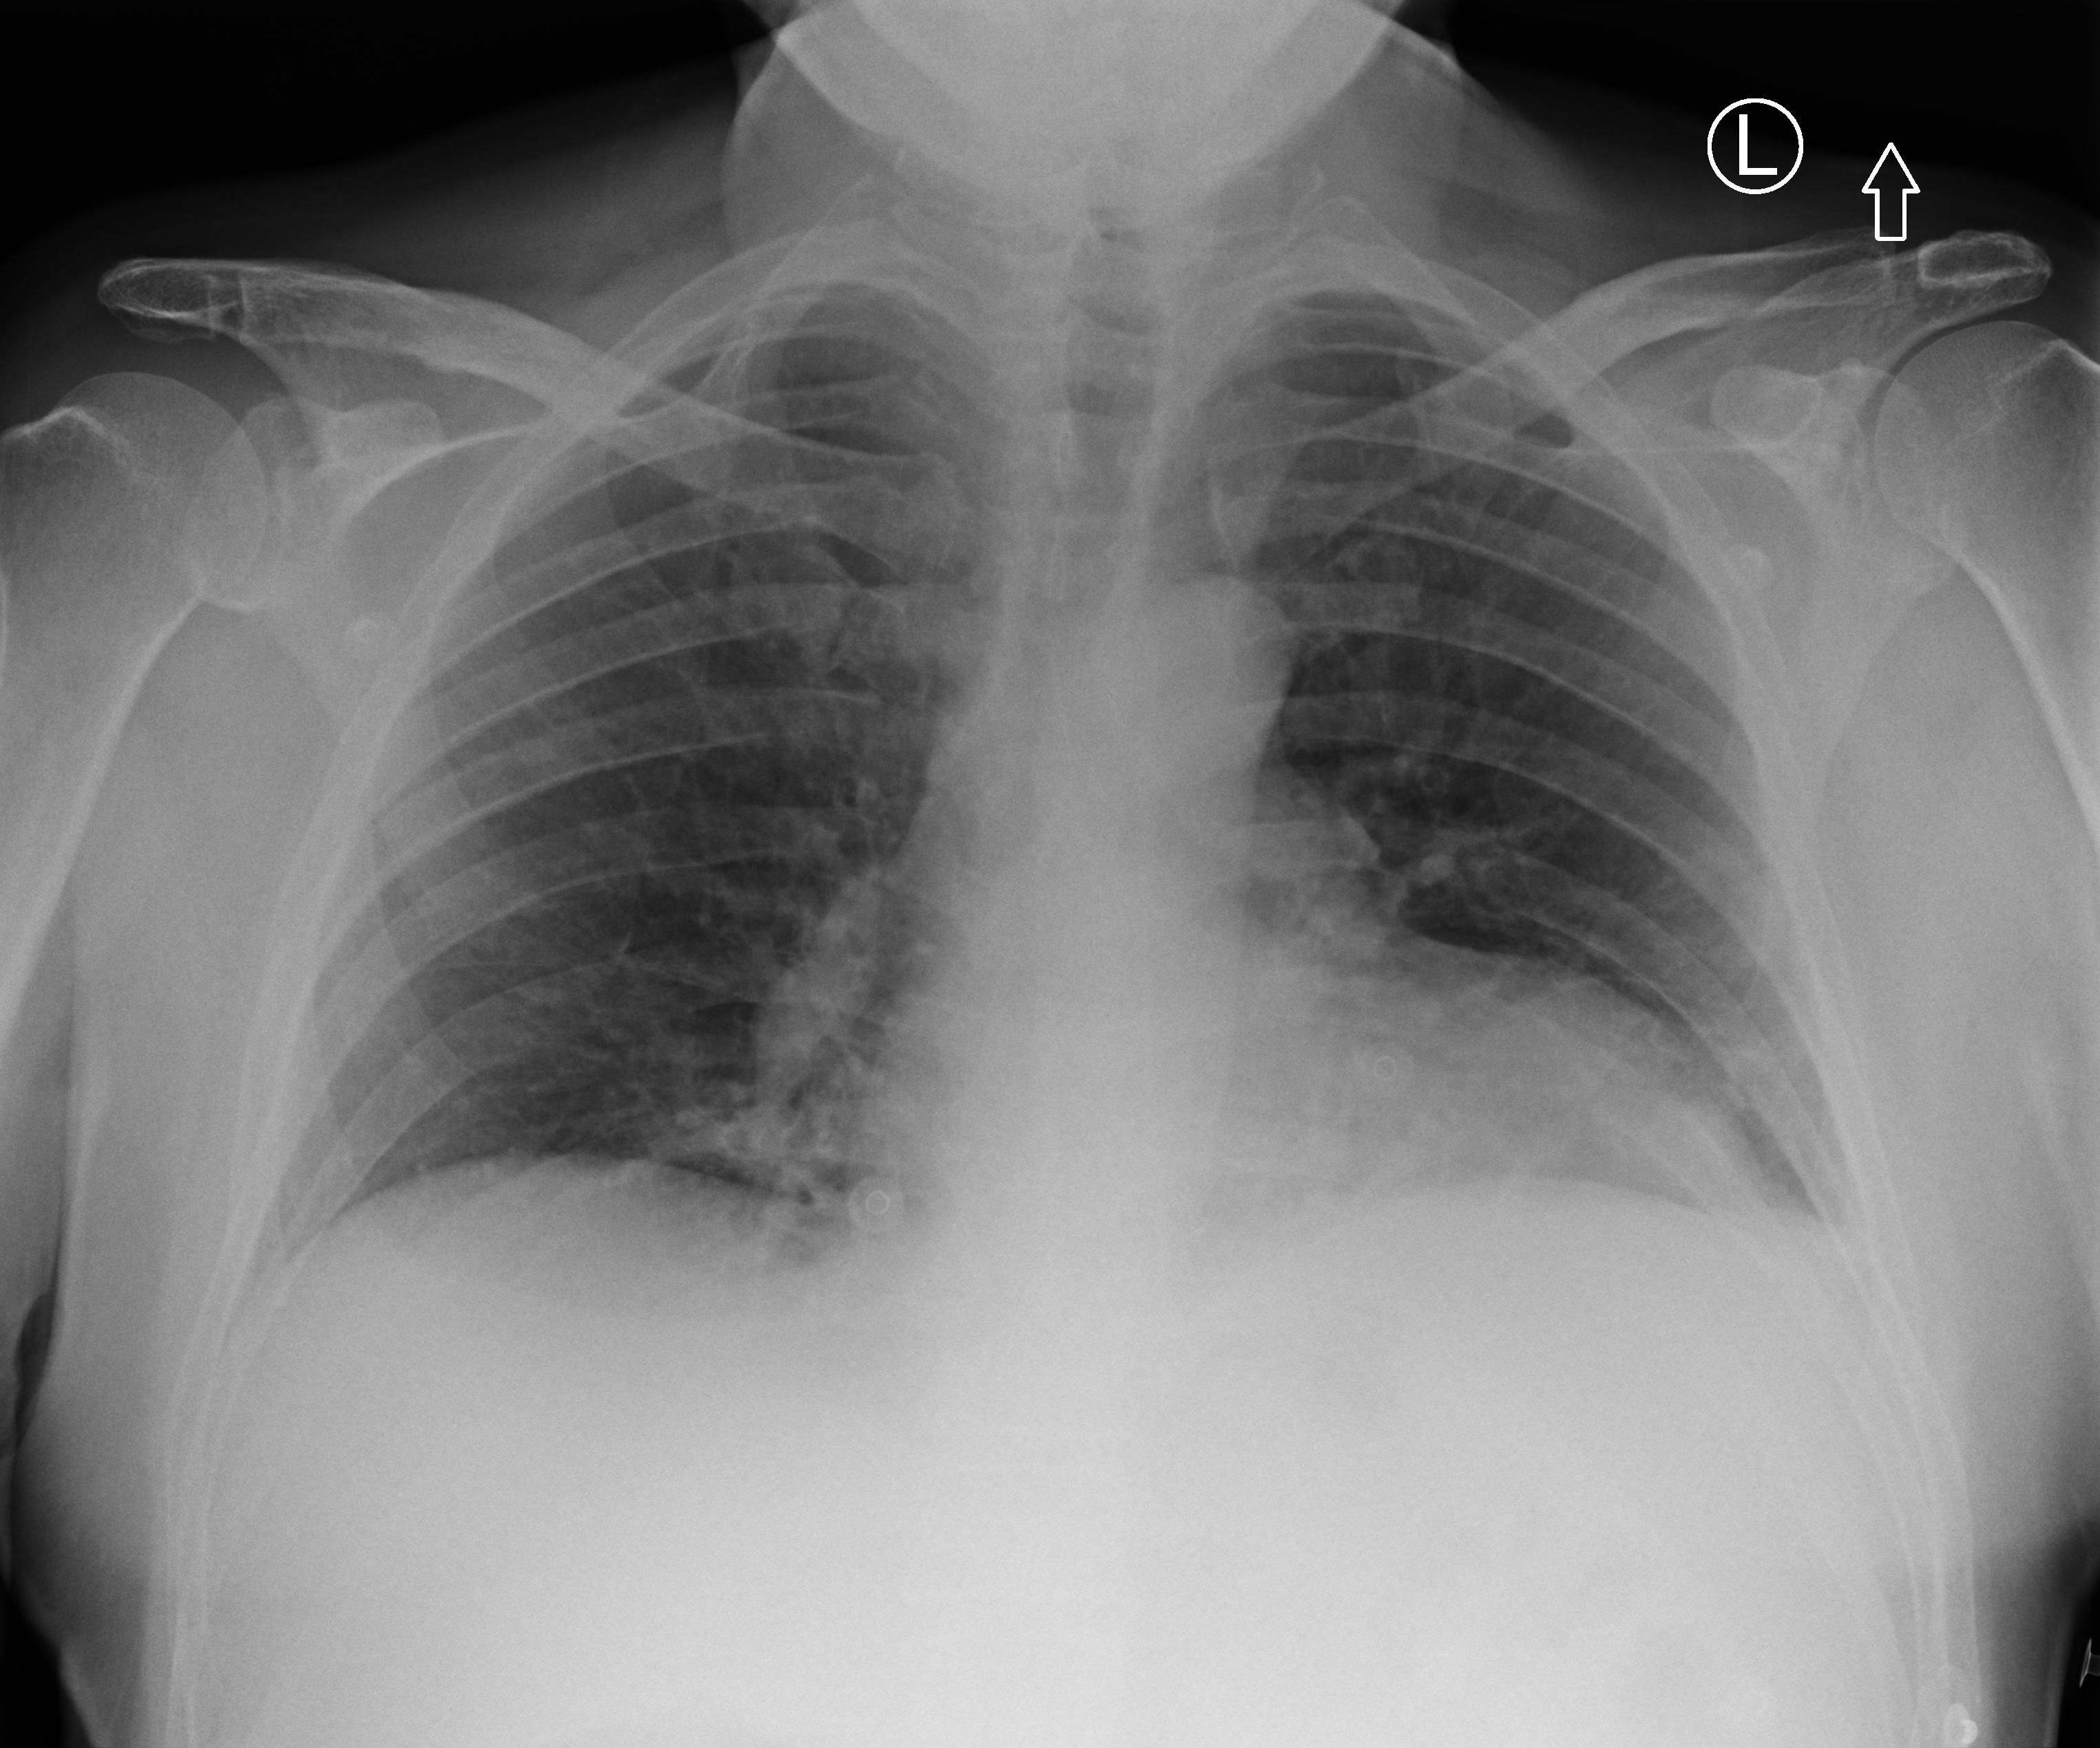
Frontal chest radiograph.
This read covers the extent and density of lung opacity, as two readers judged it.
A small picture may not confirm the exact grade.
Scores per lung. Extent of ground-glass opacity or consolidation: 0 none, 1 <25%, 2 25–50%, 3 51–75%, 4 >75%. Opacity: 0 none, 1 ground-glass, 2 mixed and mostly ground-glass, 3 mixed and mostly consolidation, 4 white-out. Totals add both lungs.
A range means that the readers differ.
Right lung extent 0, opacity 0; left lung extent 1, opacity 1. Mean totals: extent 1 of 8, opacity 1 of 8.